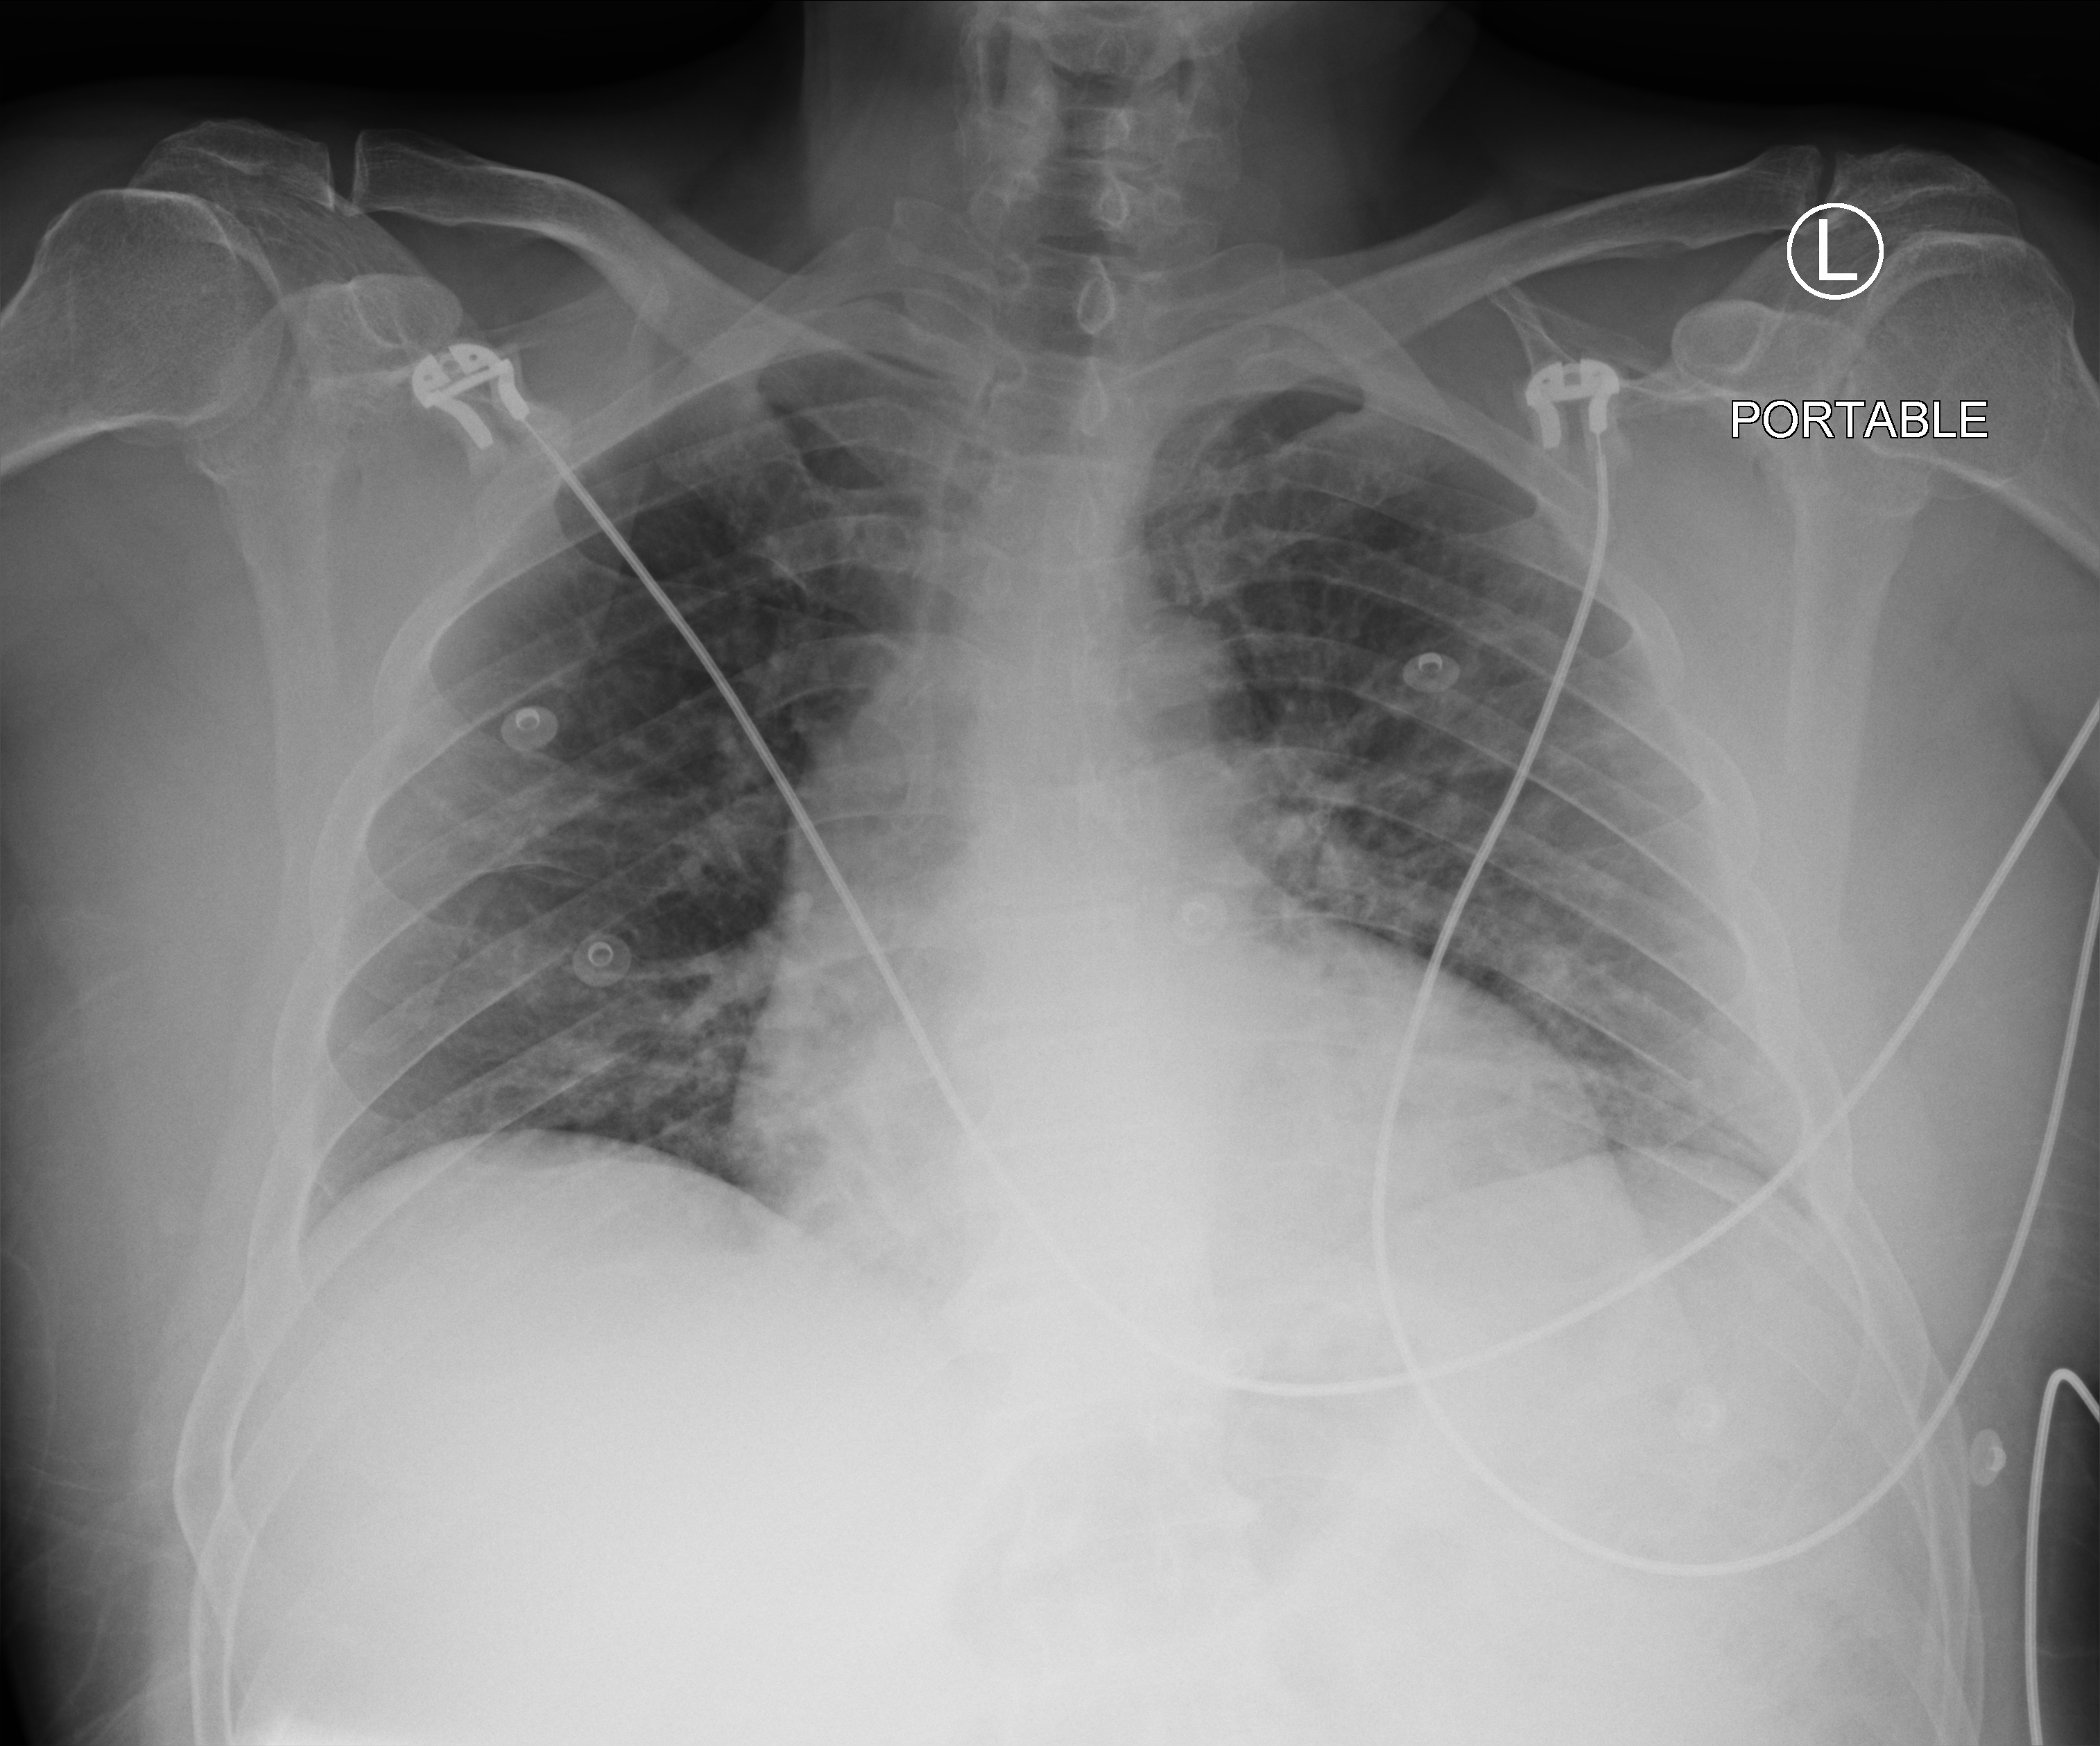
Frontal chest radiograph.
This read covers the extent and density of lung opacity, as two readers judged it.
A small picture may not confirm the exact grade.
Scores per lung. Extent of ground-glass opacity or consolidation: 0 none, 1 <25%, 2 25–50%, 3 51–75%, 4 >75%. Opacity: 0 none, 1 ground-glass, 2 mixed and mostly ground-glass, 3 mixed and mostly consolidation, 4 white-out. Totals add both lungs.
Reader 1: extent right 2, left 2 (total 4); opacity right 2, left 2 (total 4).
Reader 2: extent right 2, left 2 (total 4); opacity right 1, left 2 (total 3).